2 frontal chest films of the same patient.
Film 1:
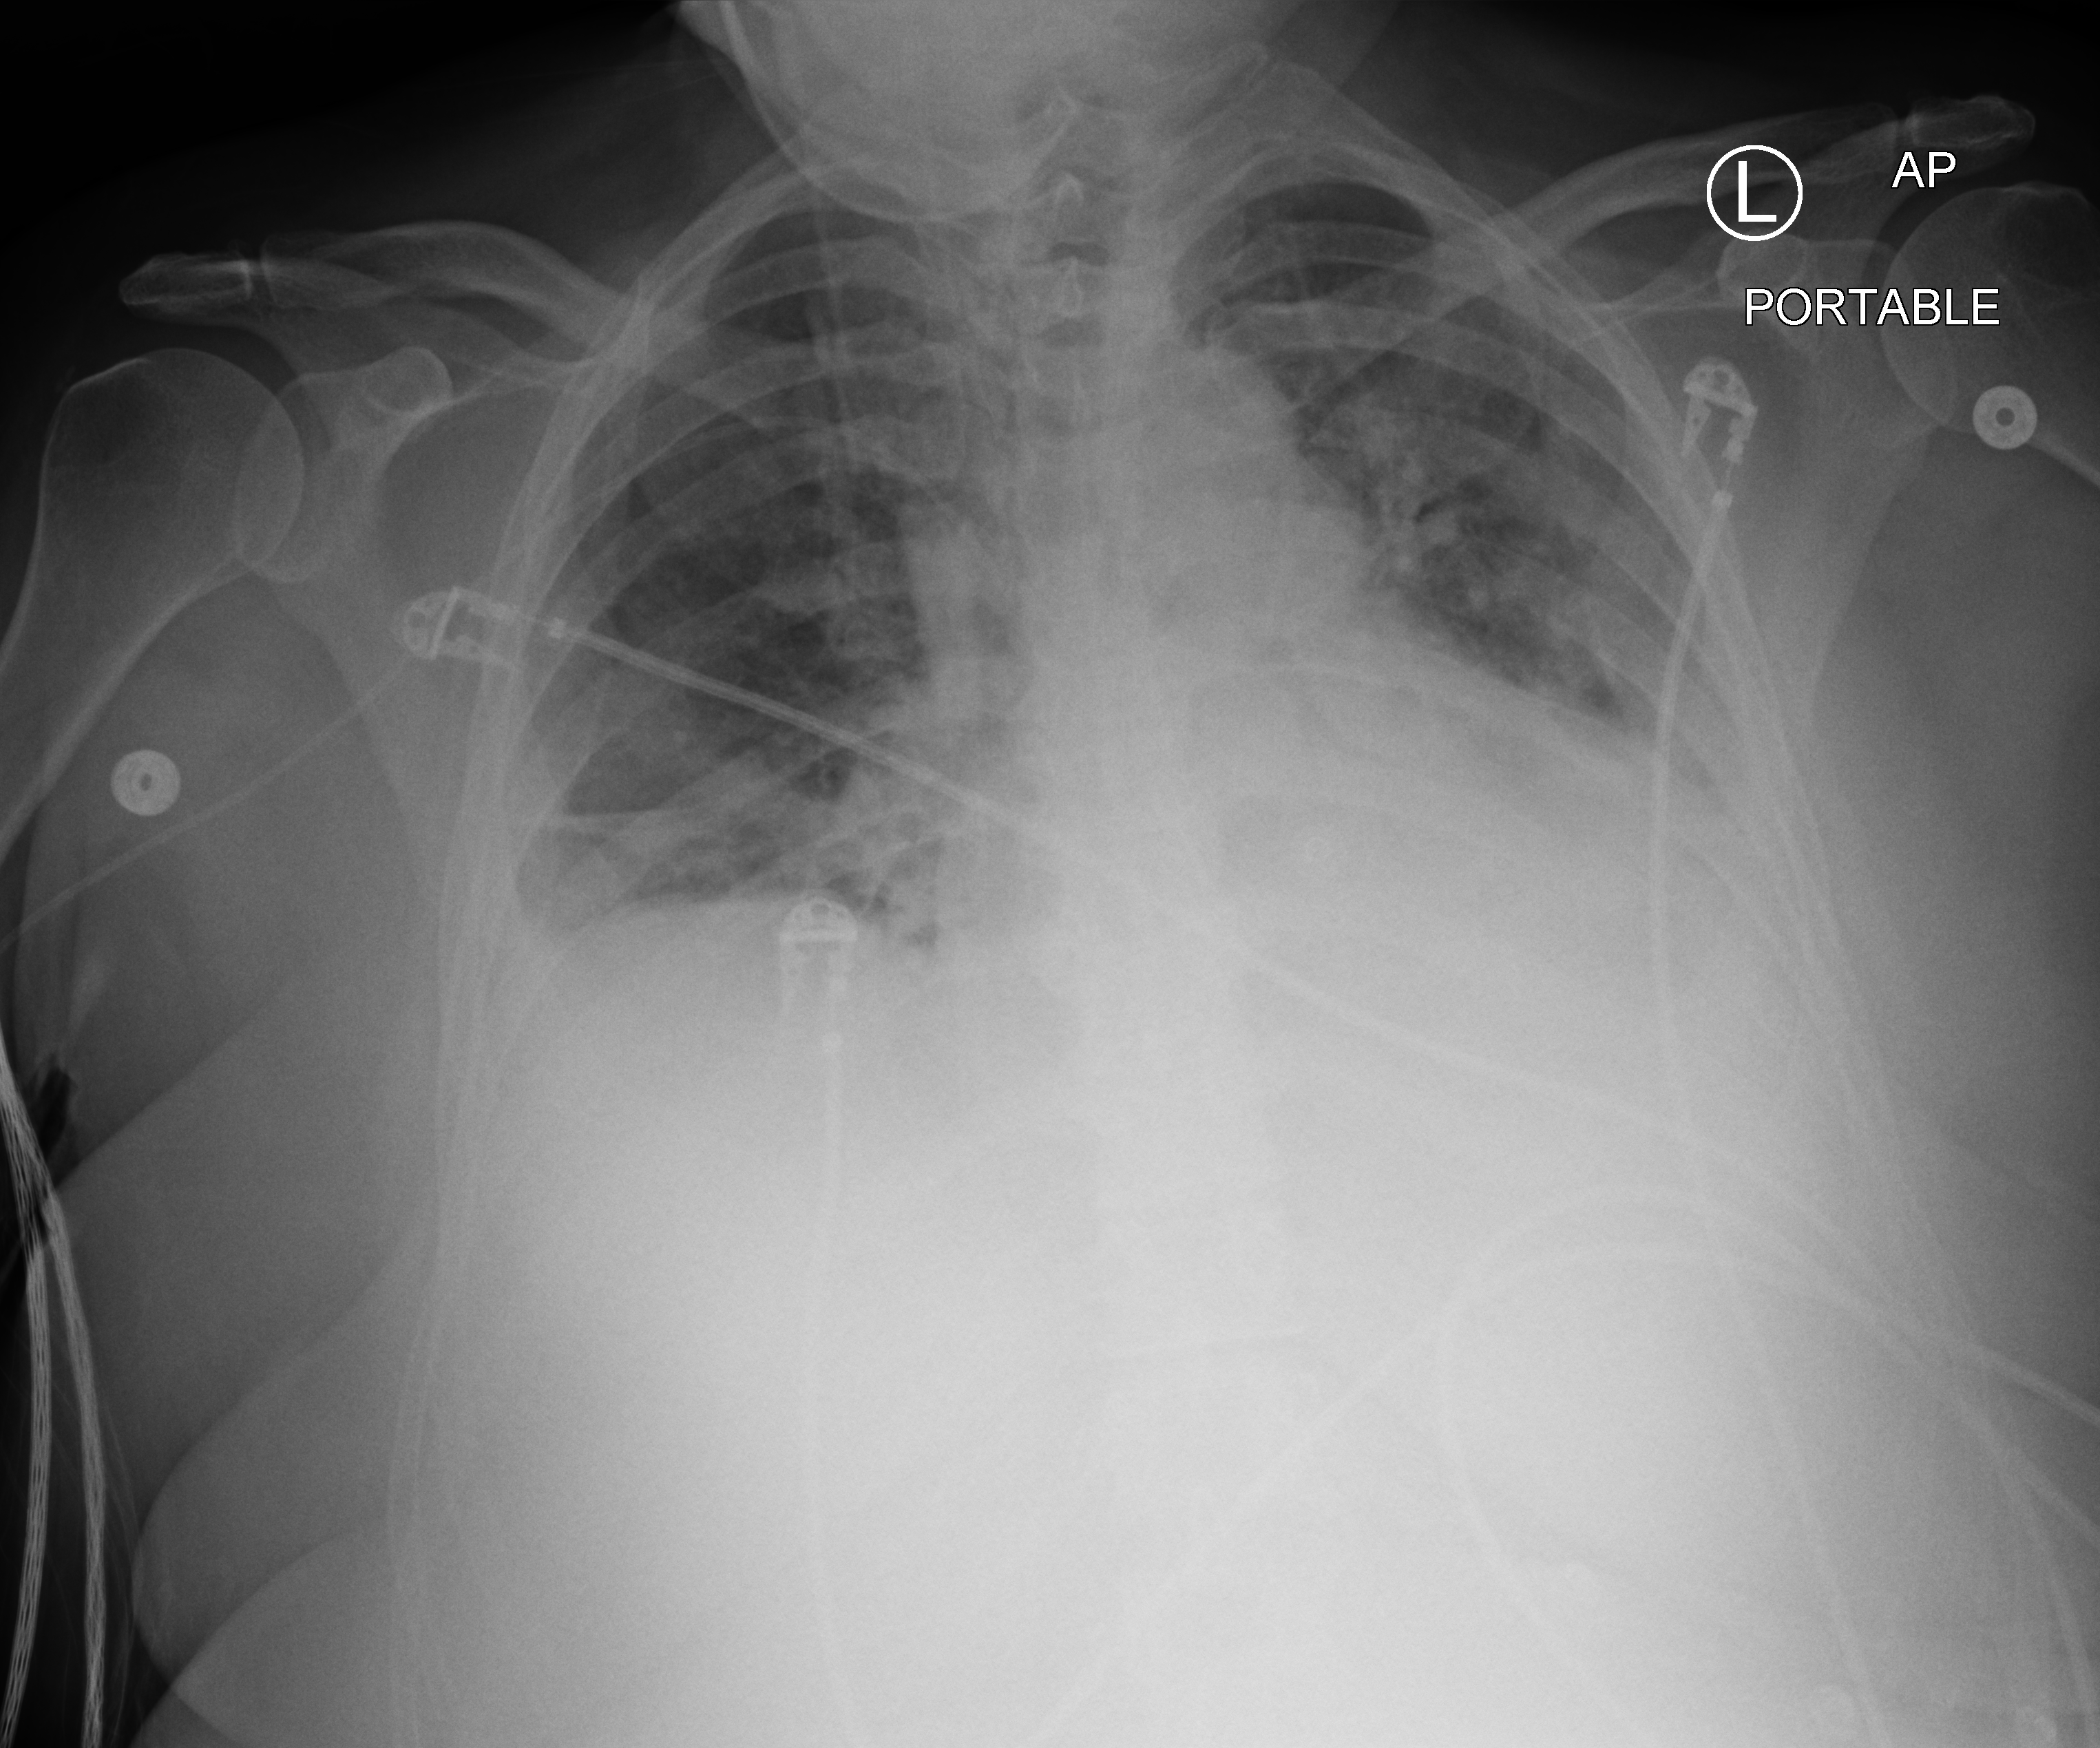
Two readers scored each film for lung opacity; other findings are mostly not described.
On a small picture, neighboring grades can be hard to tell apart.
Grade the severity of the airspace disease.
Right lung: one reader saw mixed opacity, mostly ground-glass, involving under 25%; the other saw mixed opacity, mostly consolidation, involving 25–50%. Left lung: one reader saw mixed opacity, mostly ground-glass, involving 51–75%; the other saw mixed opacity, mostly consolidation, involving 25–50%.
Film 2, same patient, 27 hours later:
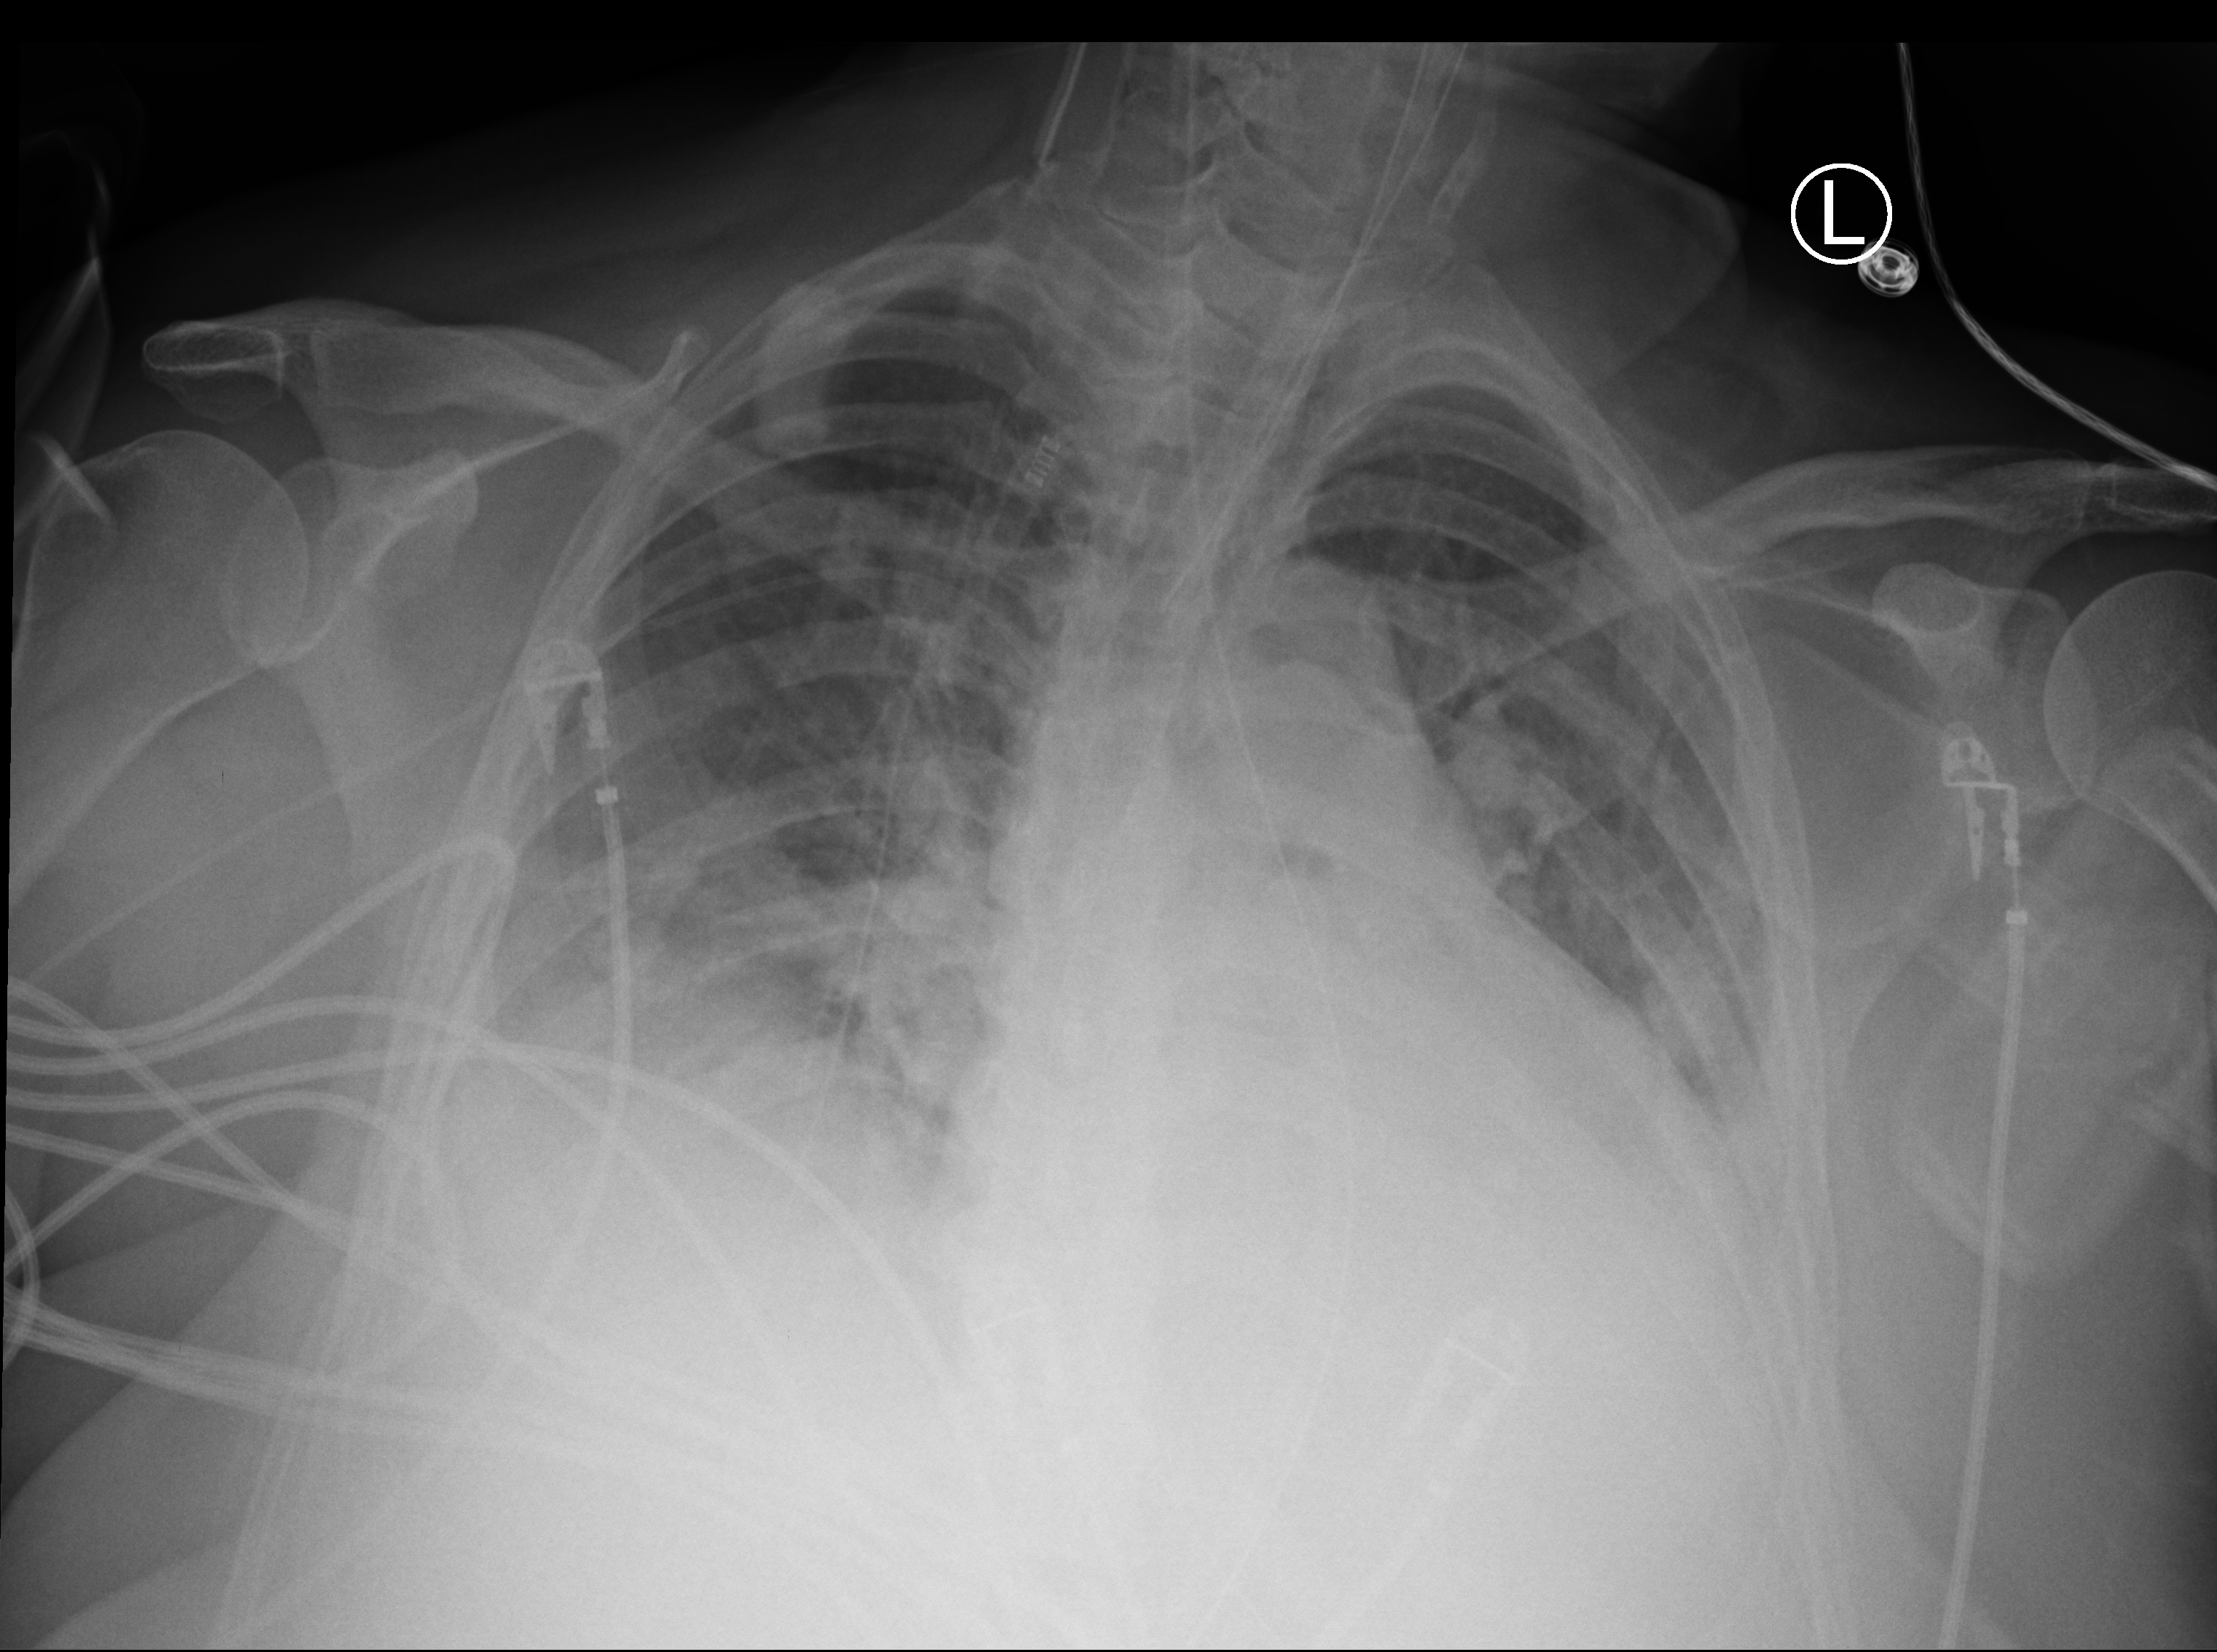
Right lung: one reader saw mixed opacity, mostly ground-glass, involving 51–75%; the other saw mixed opacity, mostly consolidation, involving 51–75%. Left lung: one reader saw mixed opacity, mostly ground-glass, involving 51–75%; the other saw mixed opacity, mostly consolidation, involving 51–75%.
Mean total extent rose from 4 of 8 on the first film to 6 on the last.